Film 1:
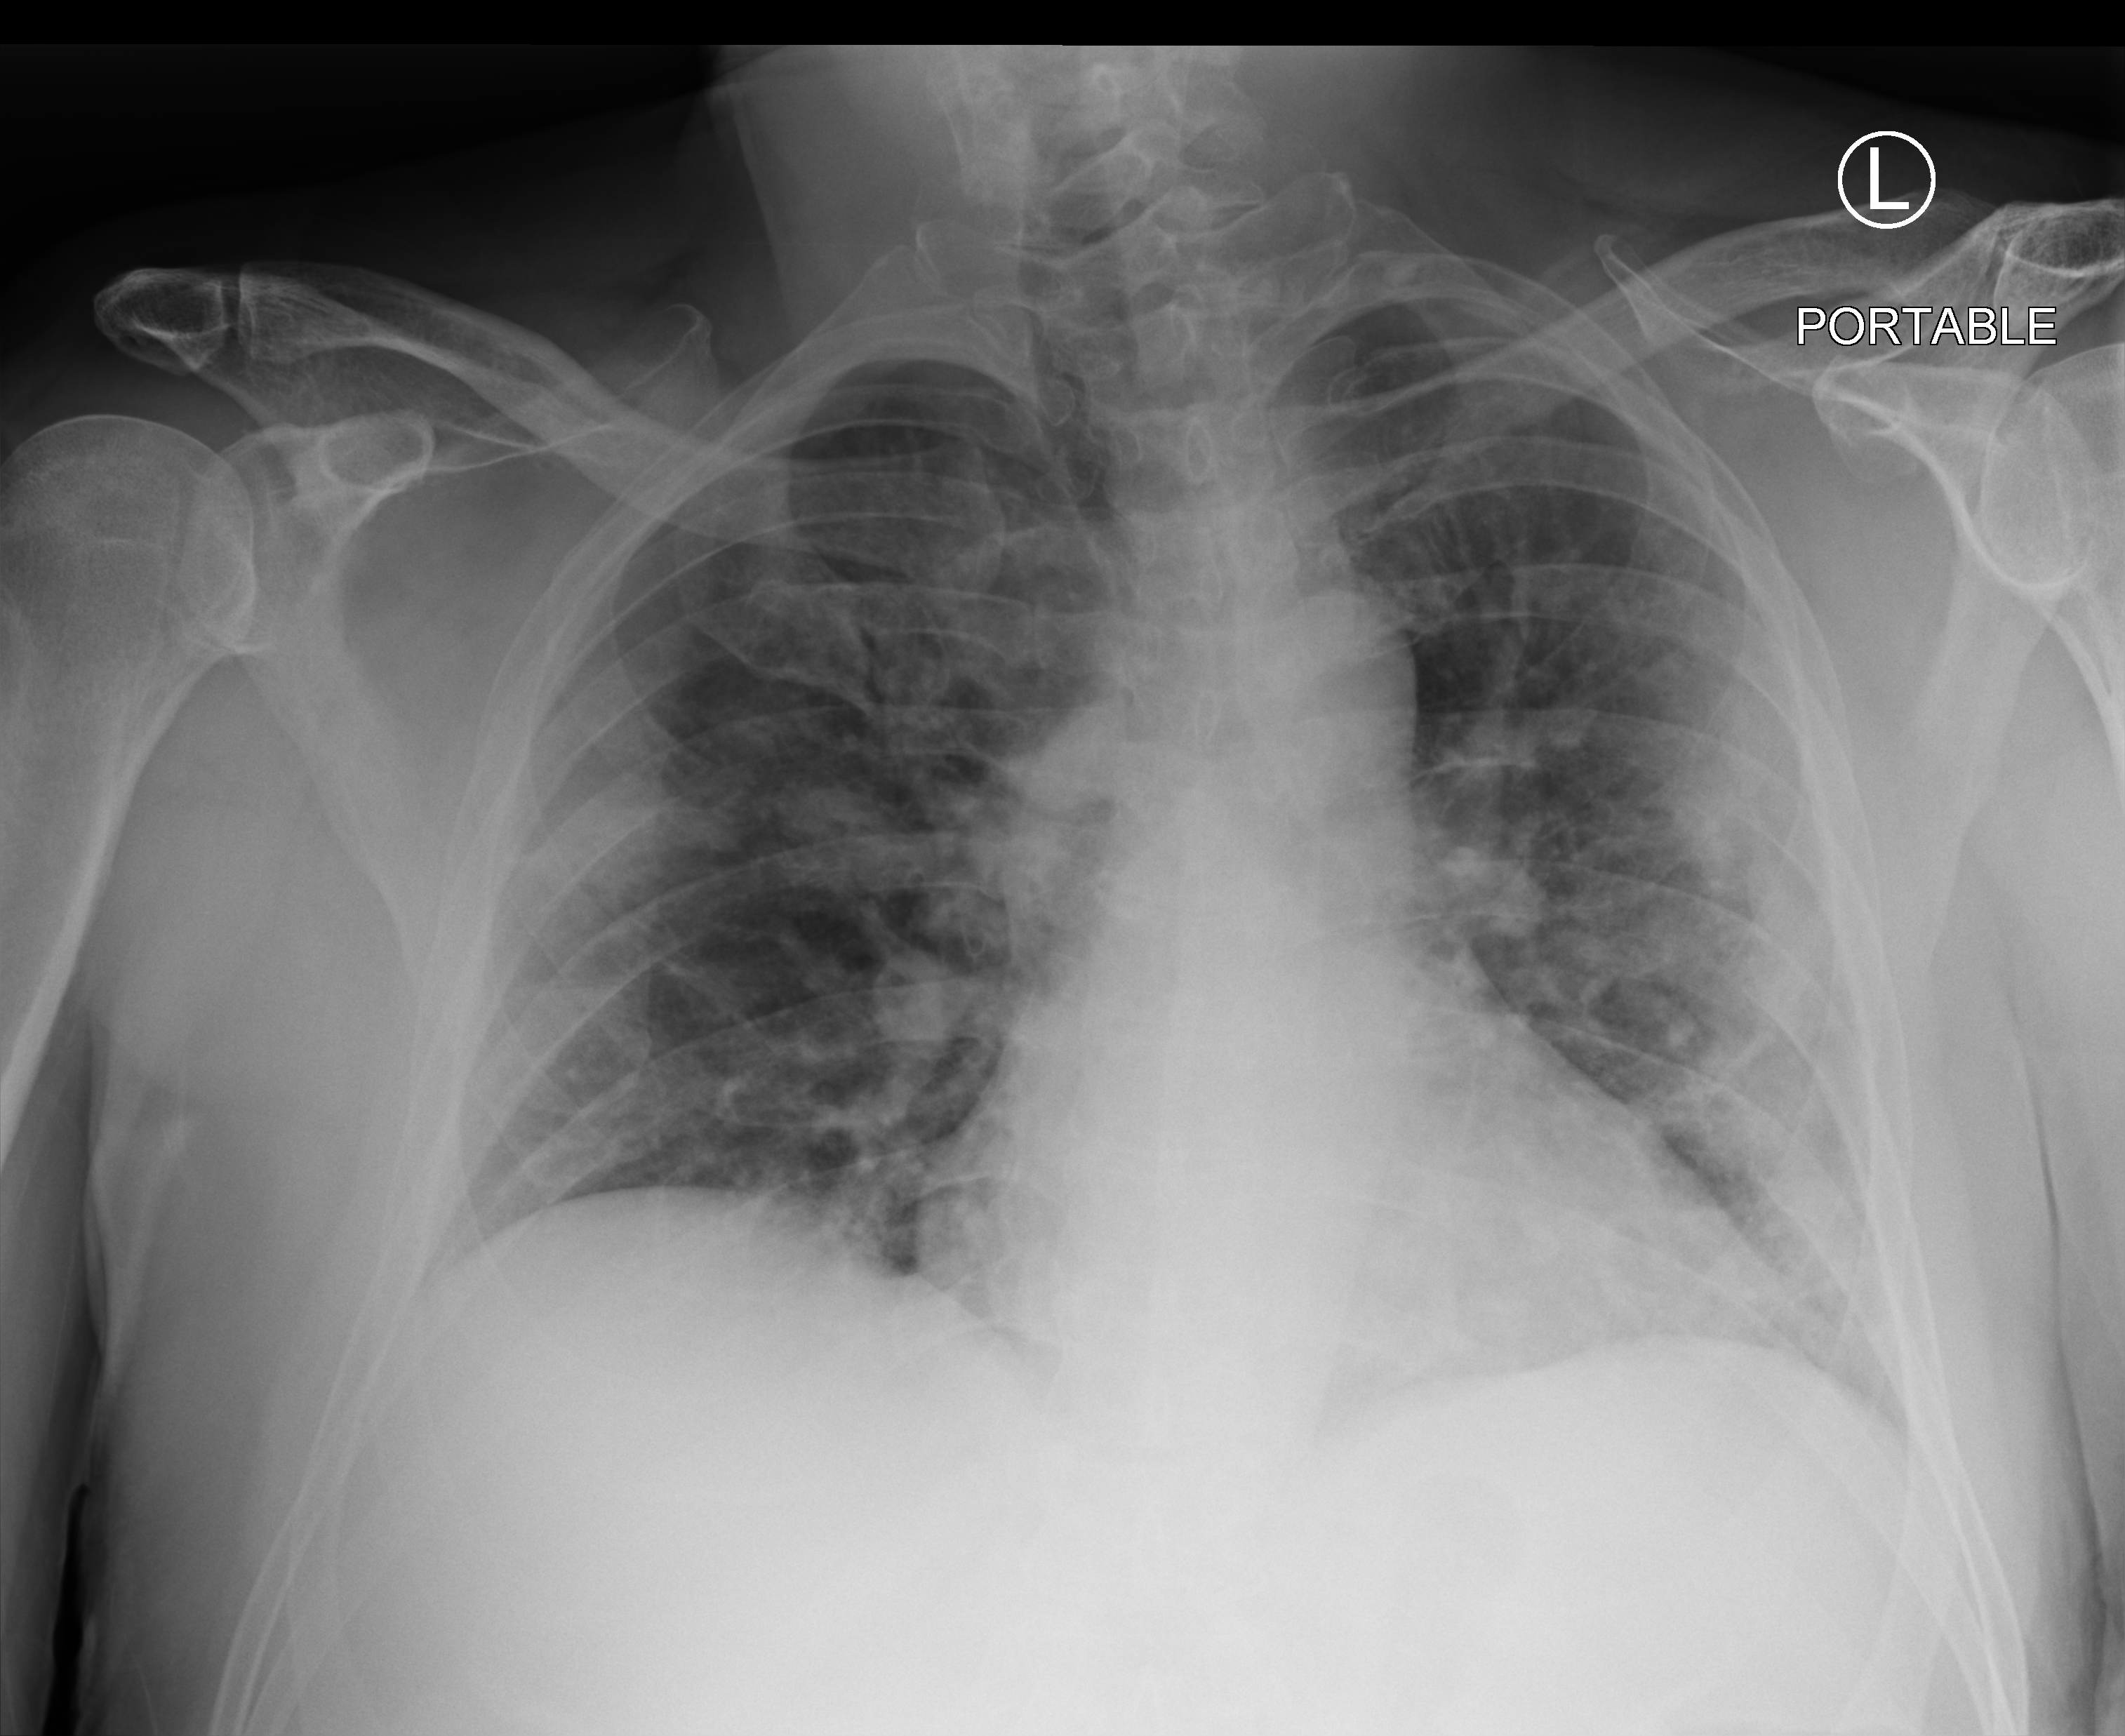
Frontal chest radiograph.
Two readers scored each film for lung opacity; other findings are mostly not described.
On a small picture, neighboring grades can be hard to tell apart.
Right lung: one reader saw mixed opacity, mostly ground-glass, involving 25–50%; the other saw mixed opacity, mostly consolidation, involving 25–50%. Left lung: one reader saw mixed opacity, mostly ground-glass, involving 51–75%; the other saw mixed opacity, mostly consolidation, involving 25–50%.
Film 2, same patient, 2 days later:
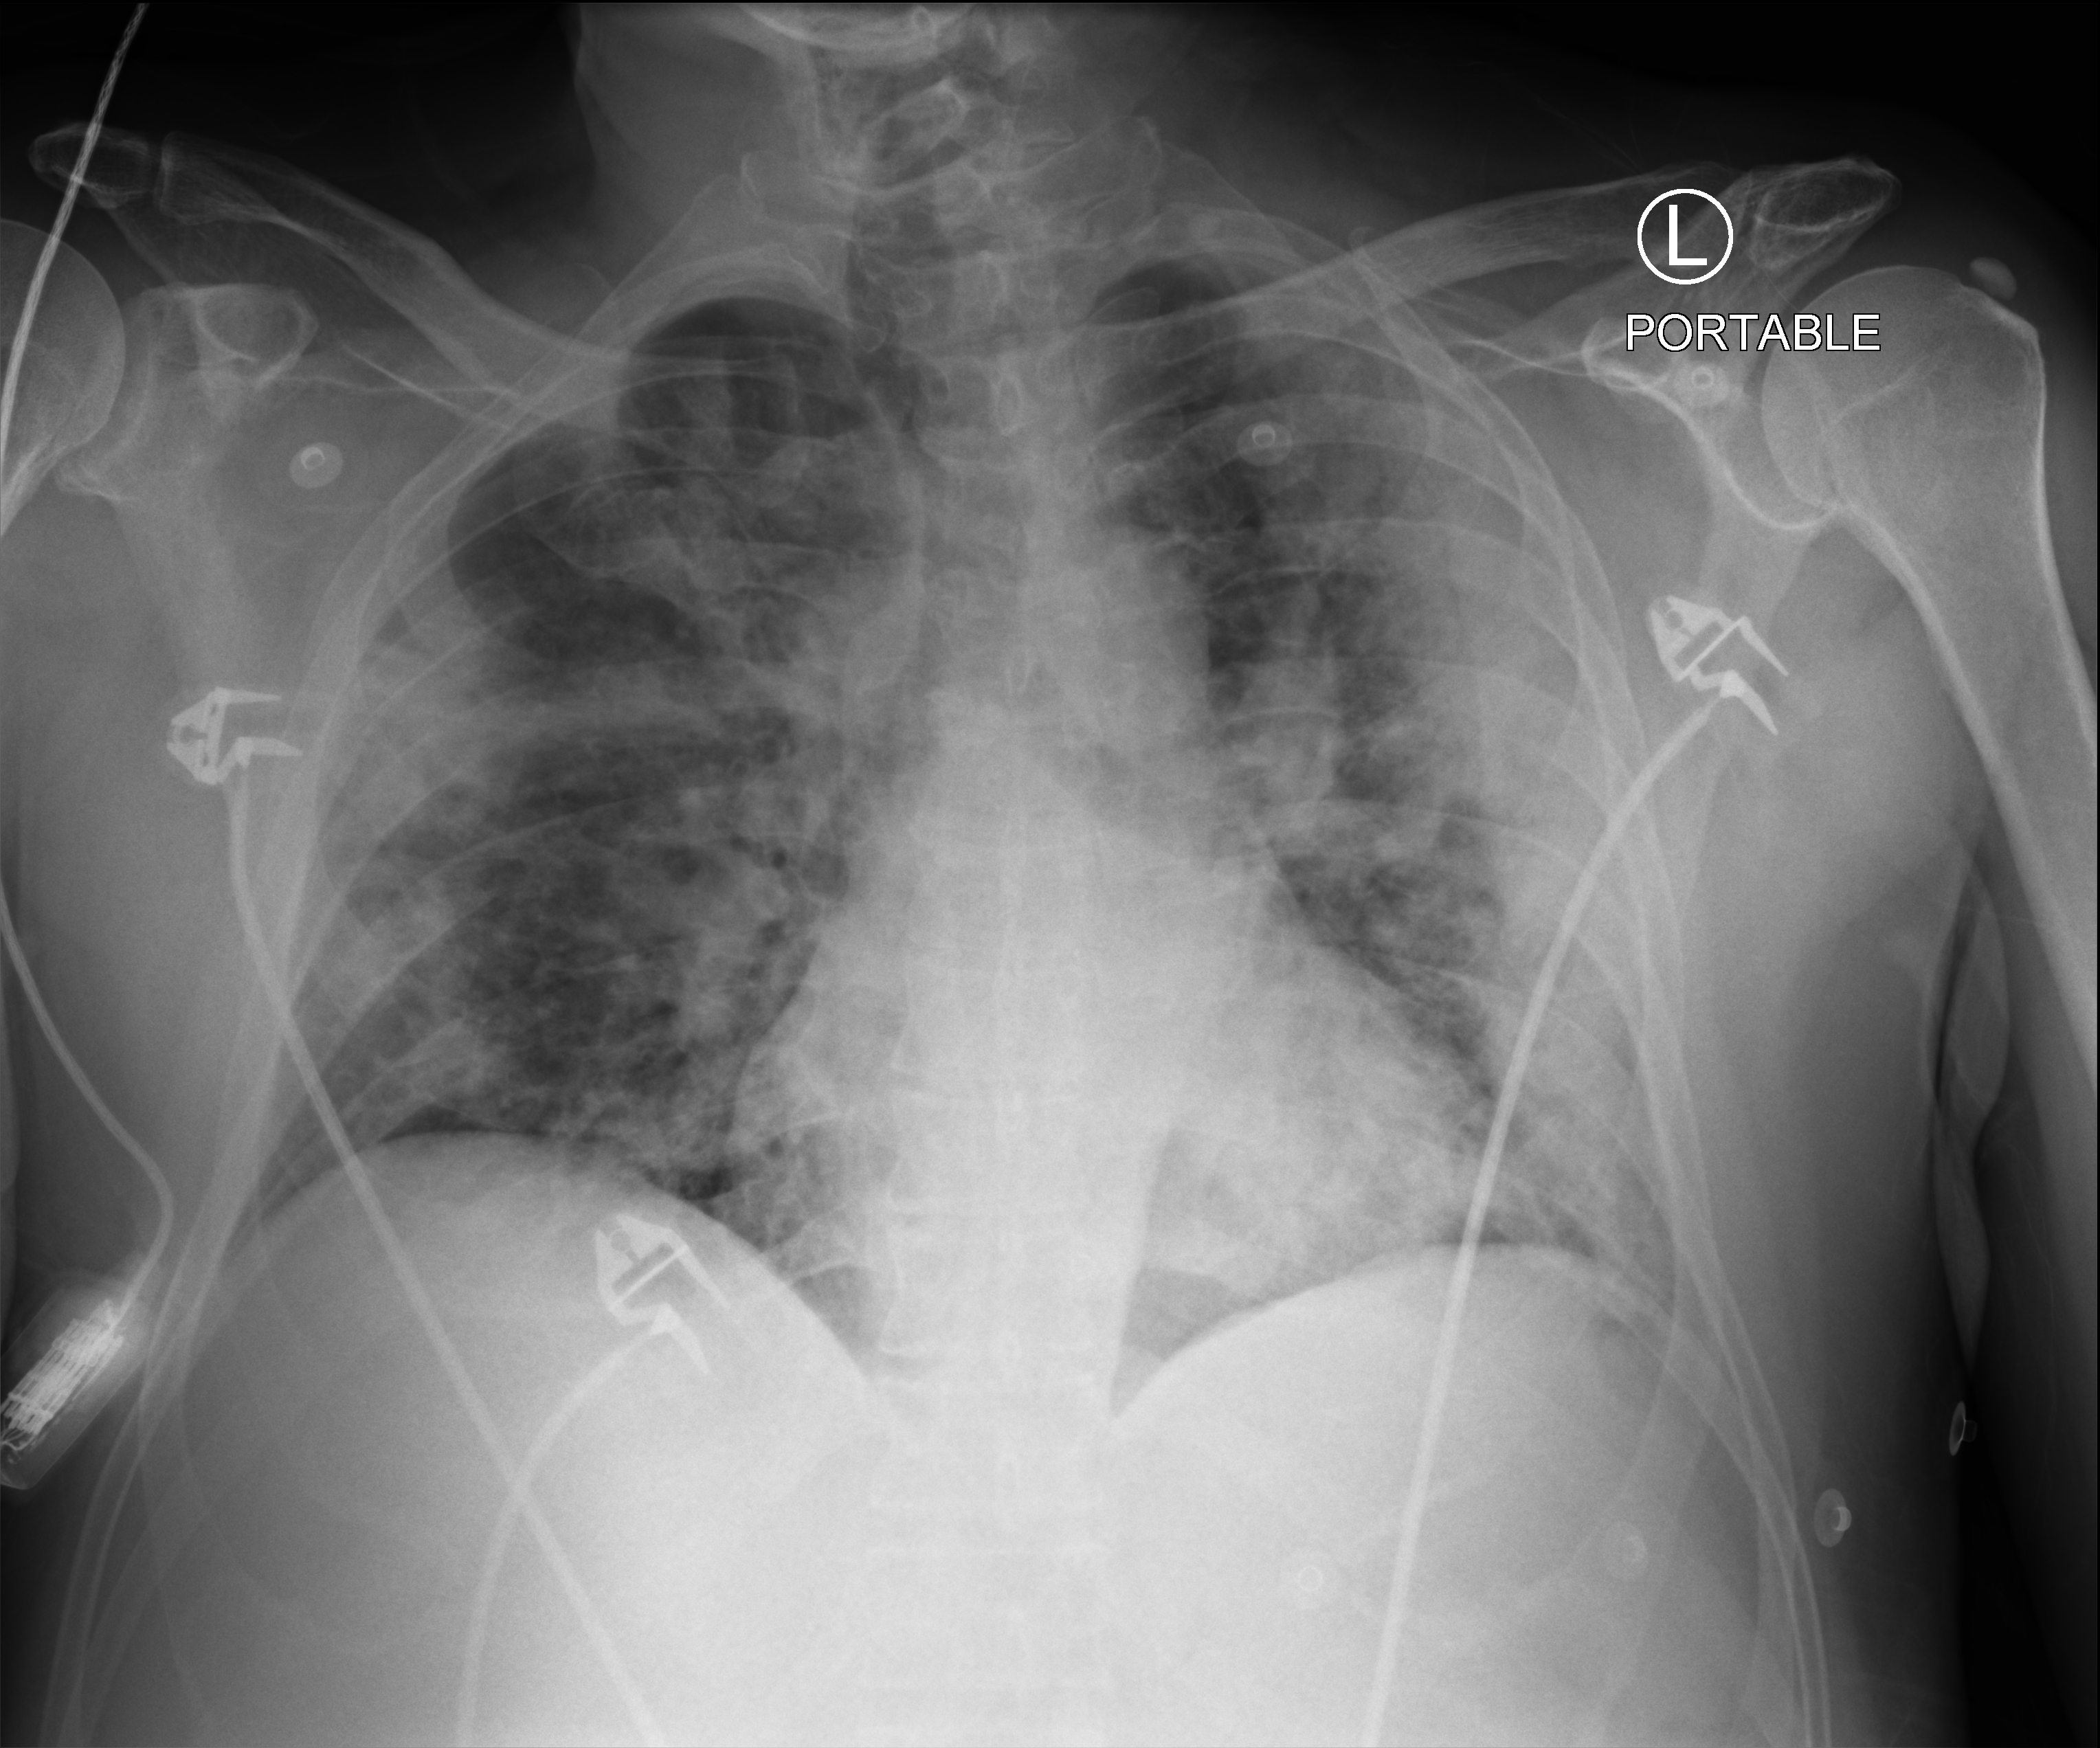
Right lung: mixed opacity, mostly consolidation, involving 51–100% (readers differ). Left lung: mixed opacity, mostly consolidation, involving 51–100% (readers differ).
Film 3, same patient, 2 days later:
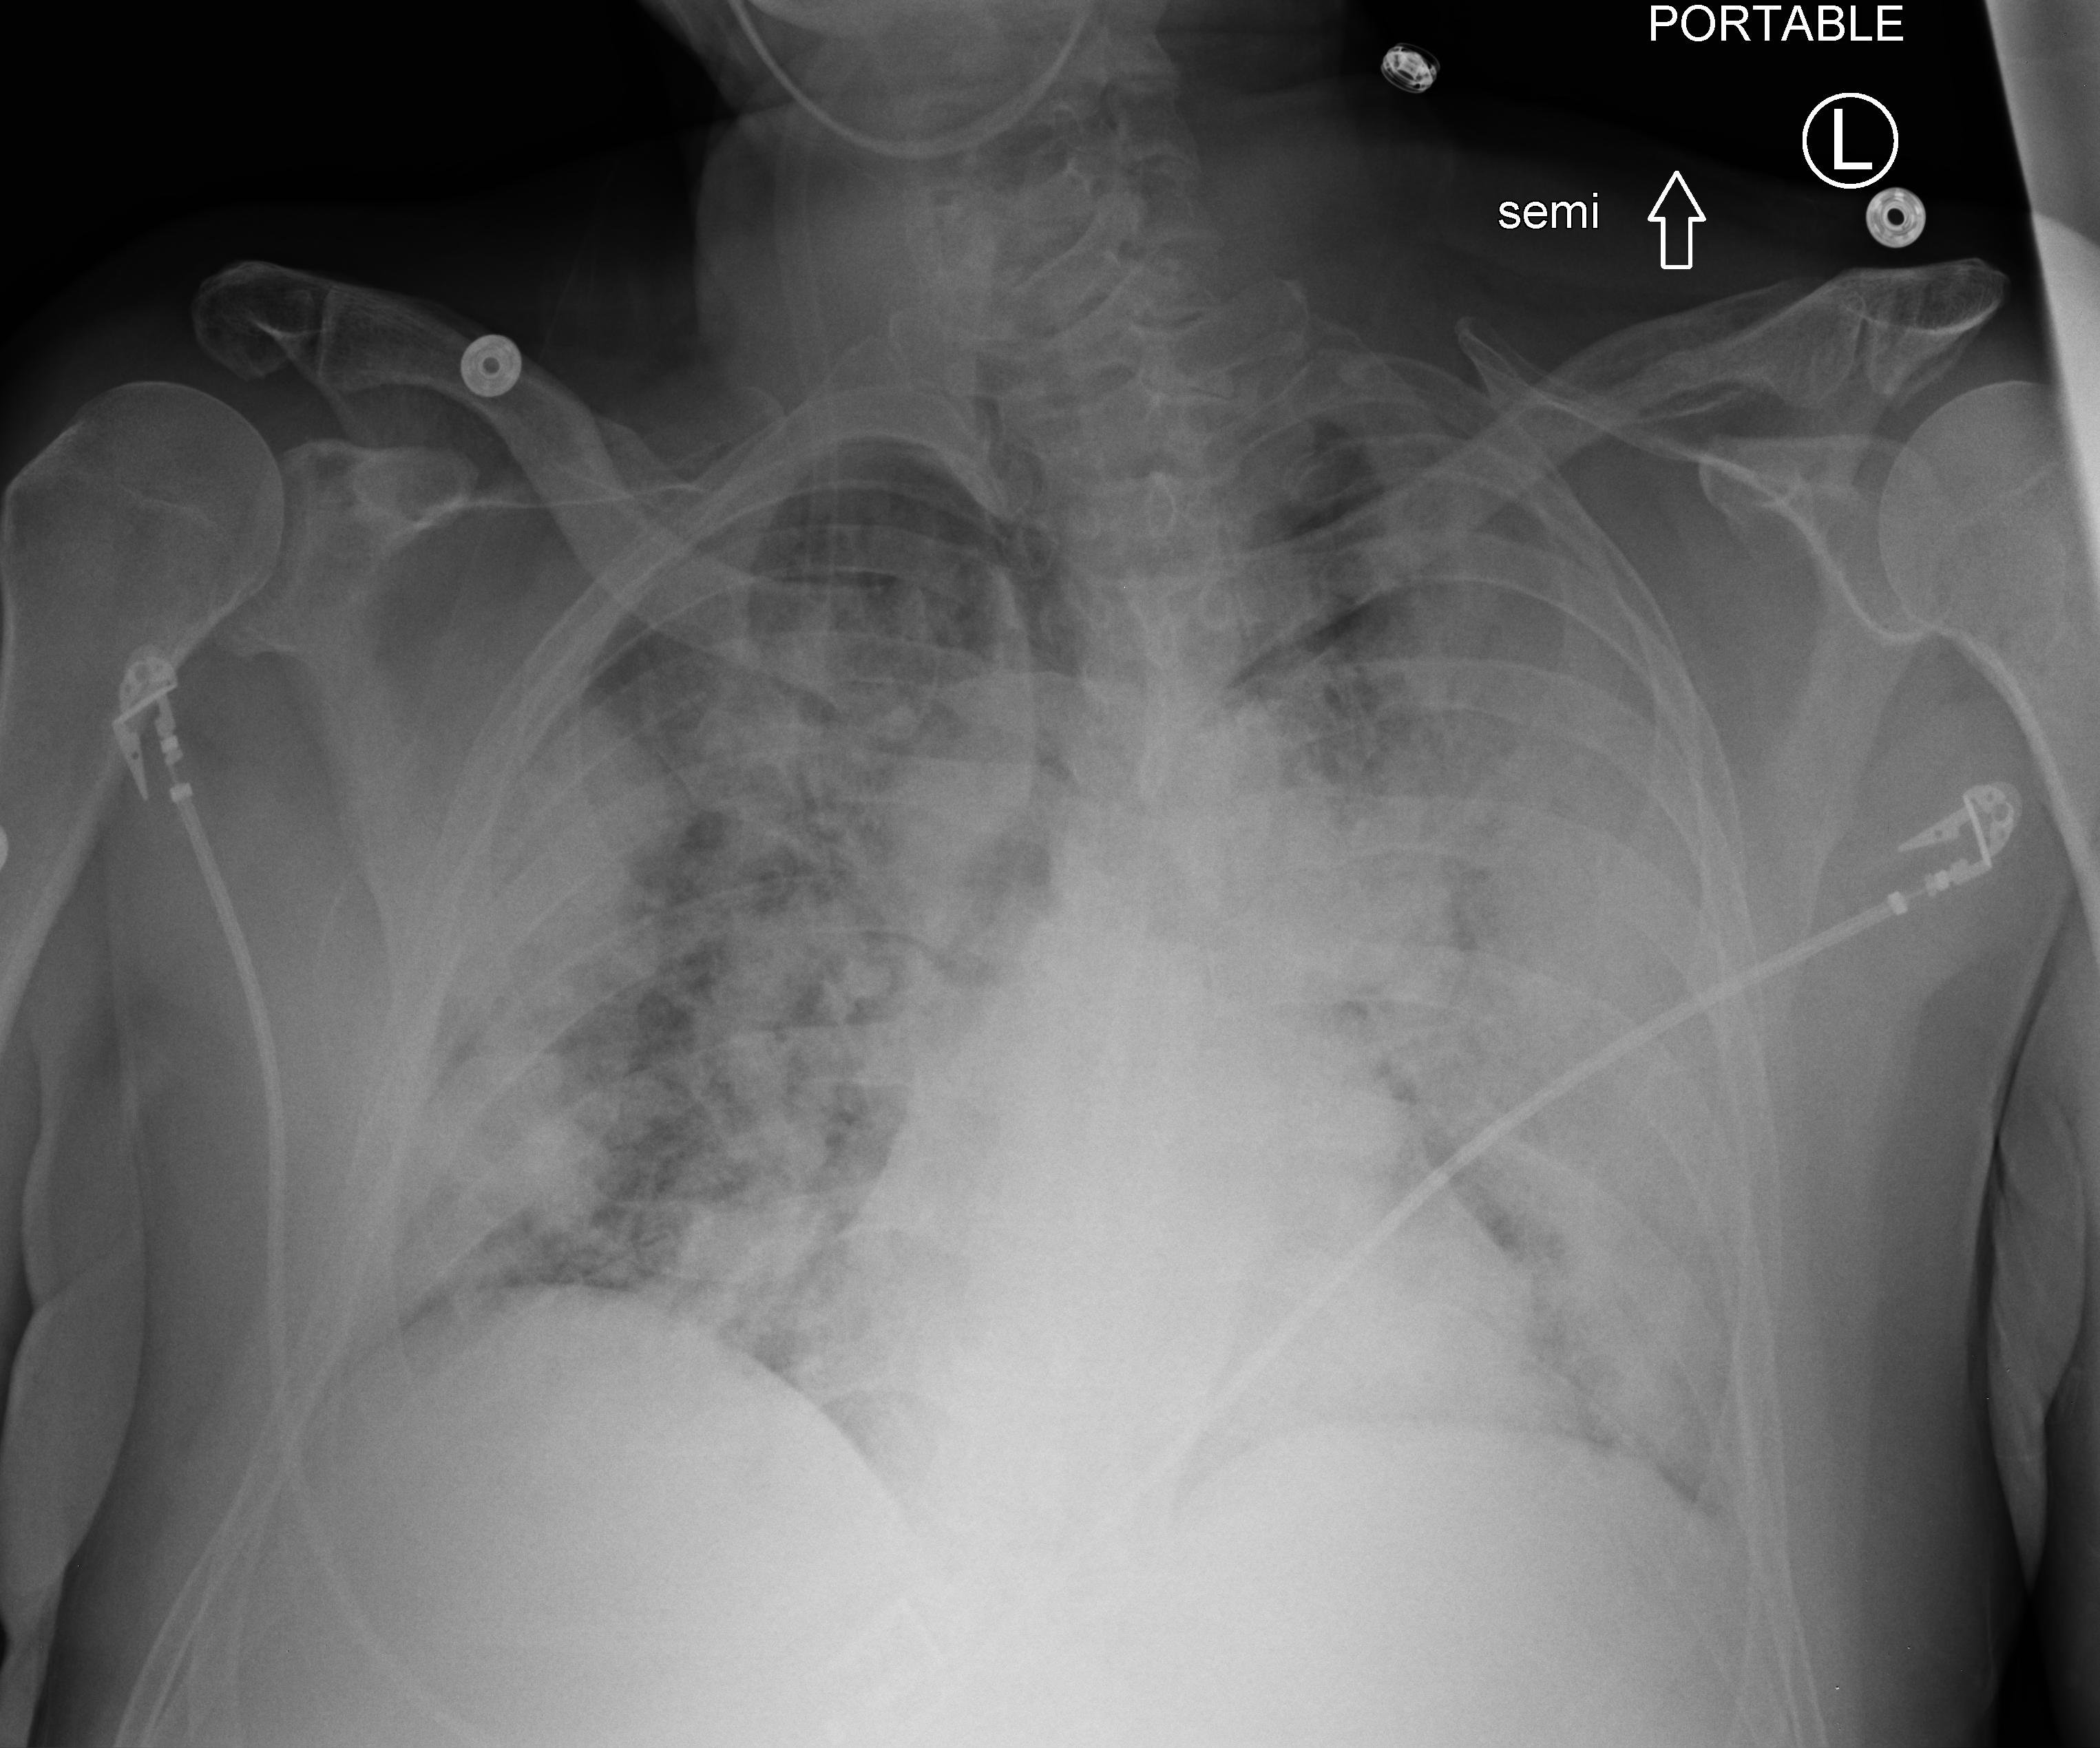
Right lung: one reader saw the densest grade of opacity (grade 4, white-out), involving over 75%; the other saw mixed opacity, mostly consolidation, involving over 75%. Left lung: the densest grade of opacity (grade 4, white-out), involving over 75%.
Mean total extent rose from 4.5 of 8 on the first film to 8 on the last.